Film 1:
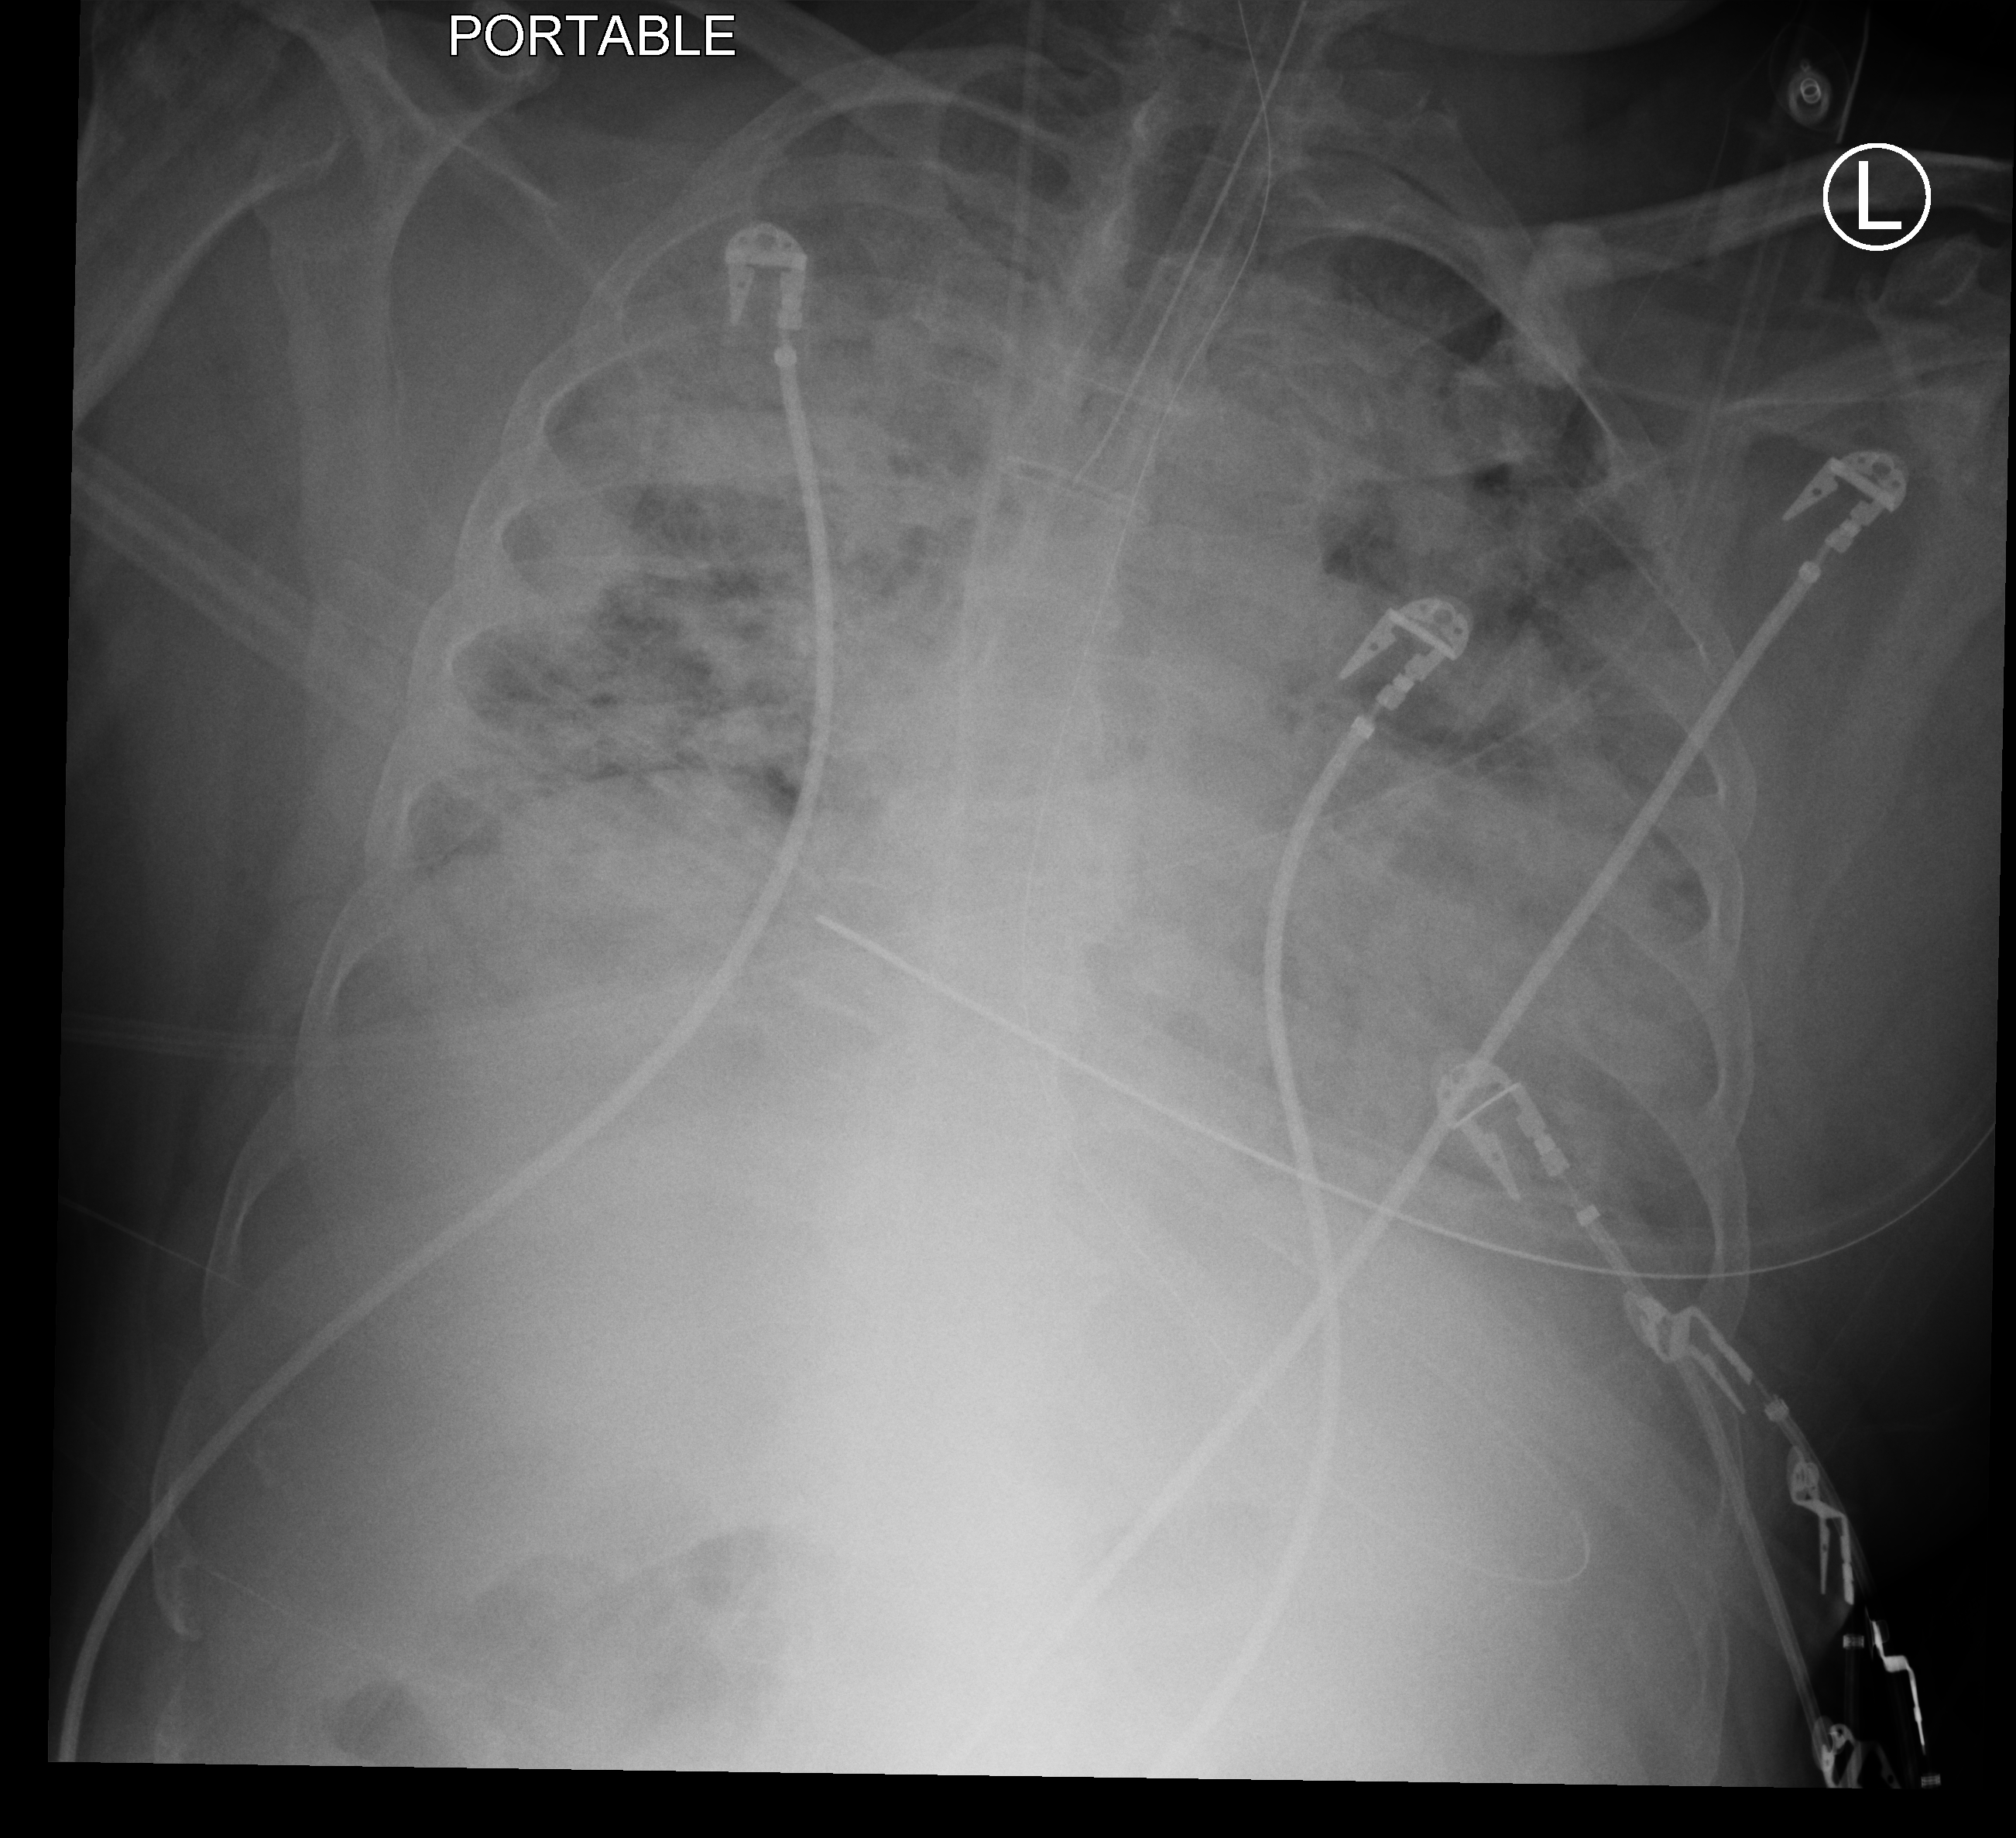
Chest X-ray, frontal view.
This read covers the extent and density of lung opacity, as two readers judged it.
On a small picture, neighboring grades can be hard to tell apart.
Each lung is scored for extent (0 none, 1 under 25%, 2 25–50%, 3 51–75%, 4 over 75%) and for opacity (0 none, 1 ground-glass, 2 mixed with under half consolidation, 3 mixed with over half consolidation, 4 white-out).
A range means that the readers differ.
Right lung extent 4, opacity 3; left lung extent 4, opacity 3. Mean totals: extent 8 of 8, opacity 6 of 8.
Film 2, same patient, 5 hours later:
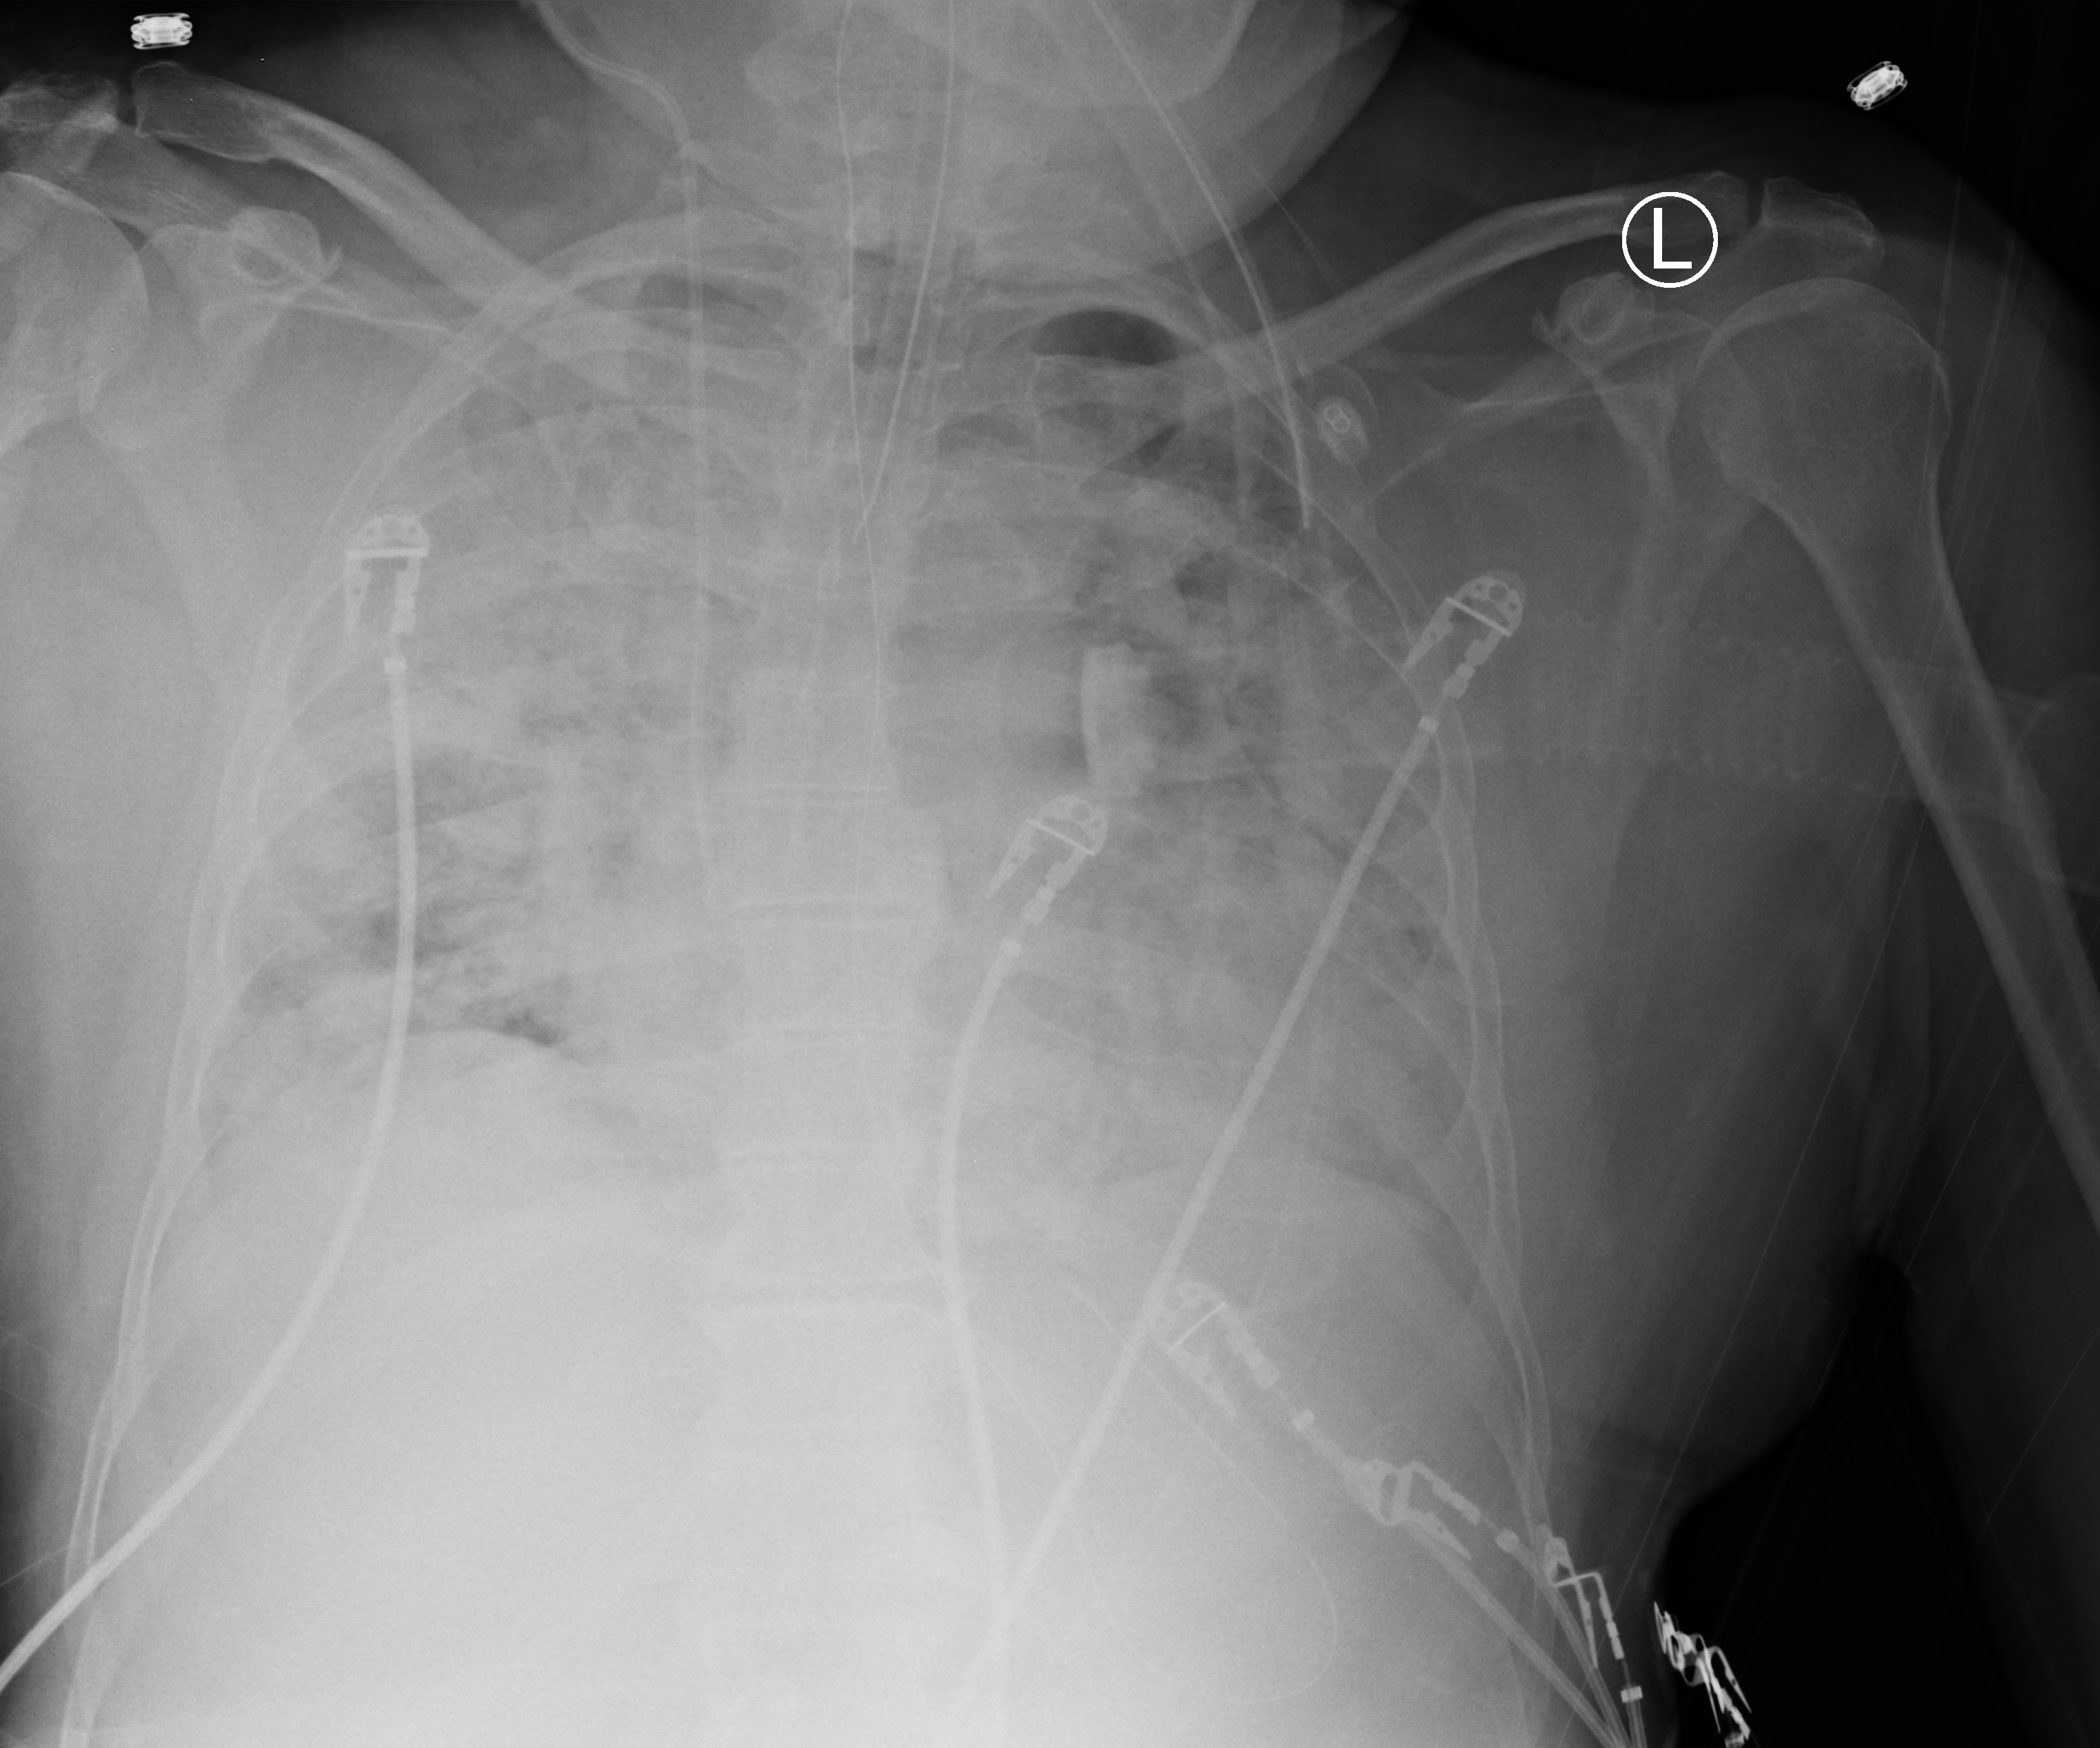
Right lung extent 4, opacity 4; left lung extent 4, opacity 4. Mean totals: extent 8 of 8, opacity 8 of 8.
The first and last films have the same mean total extent, 8 of 8.